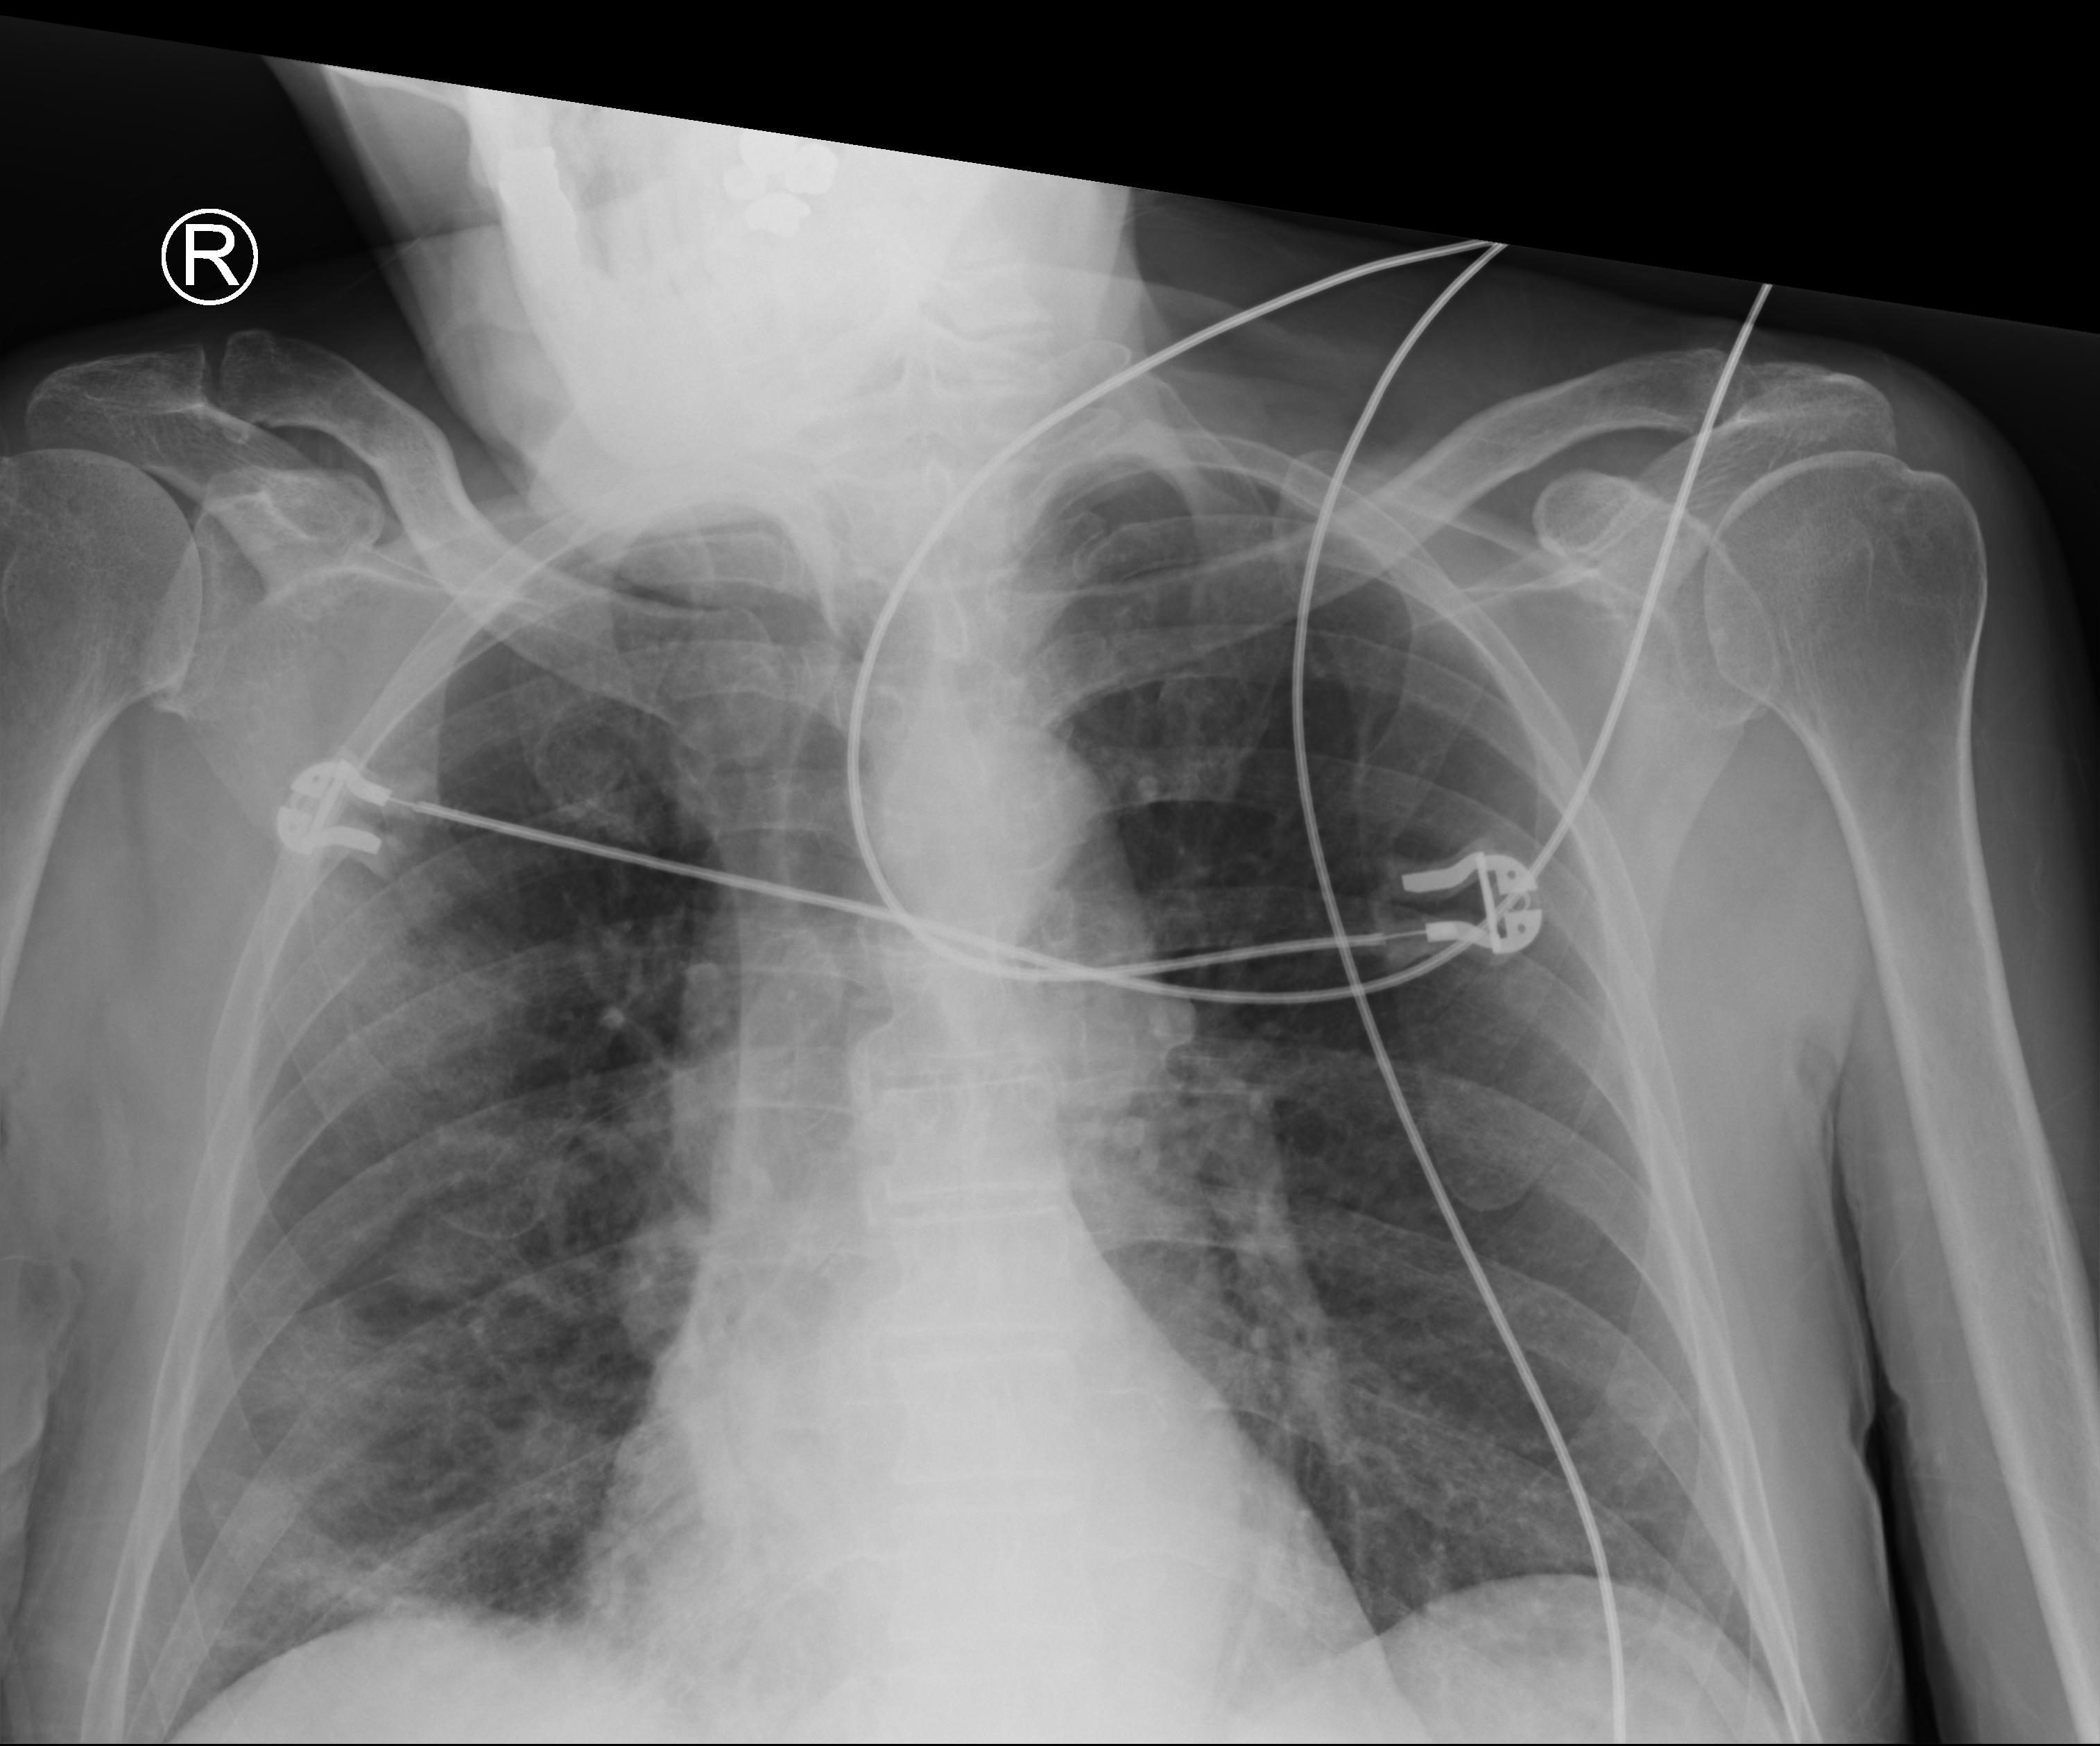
Chest X-ray, frontal view.
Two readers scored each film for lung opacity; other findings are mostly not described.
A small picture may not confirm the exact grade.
Right lung: one reader saw ground-glass opacity, involving 51–75%; the other saw mixed opacity, mostly ground-glass, involving 51–75%. Left lung: clear to one reader; ground-glass opacity involving under 25% to the other.